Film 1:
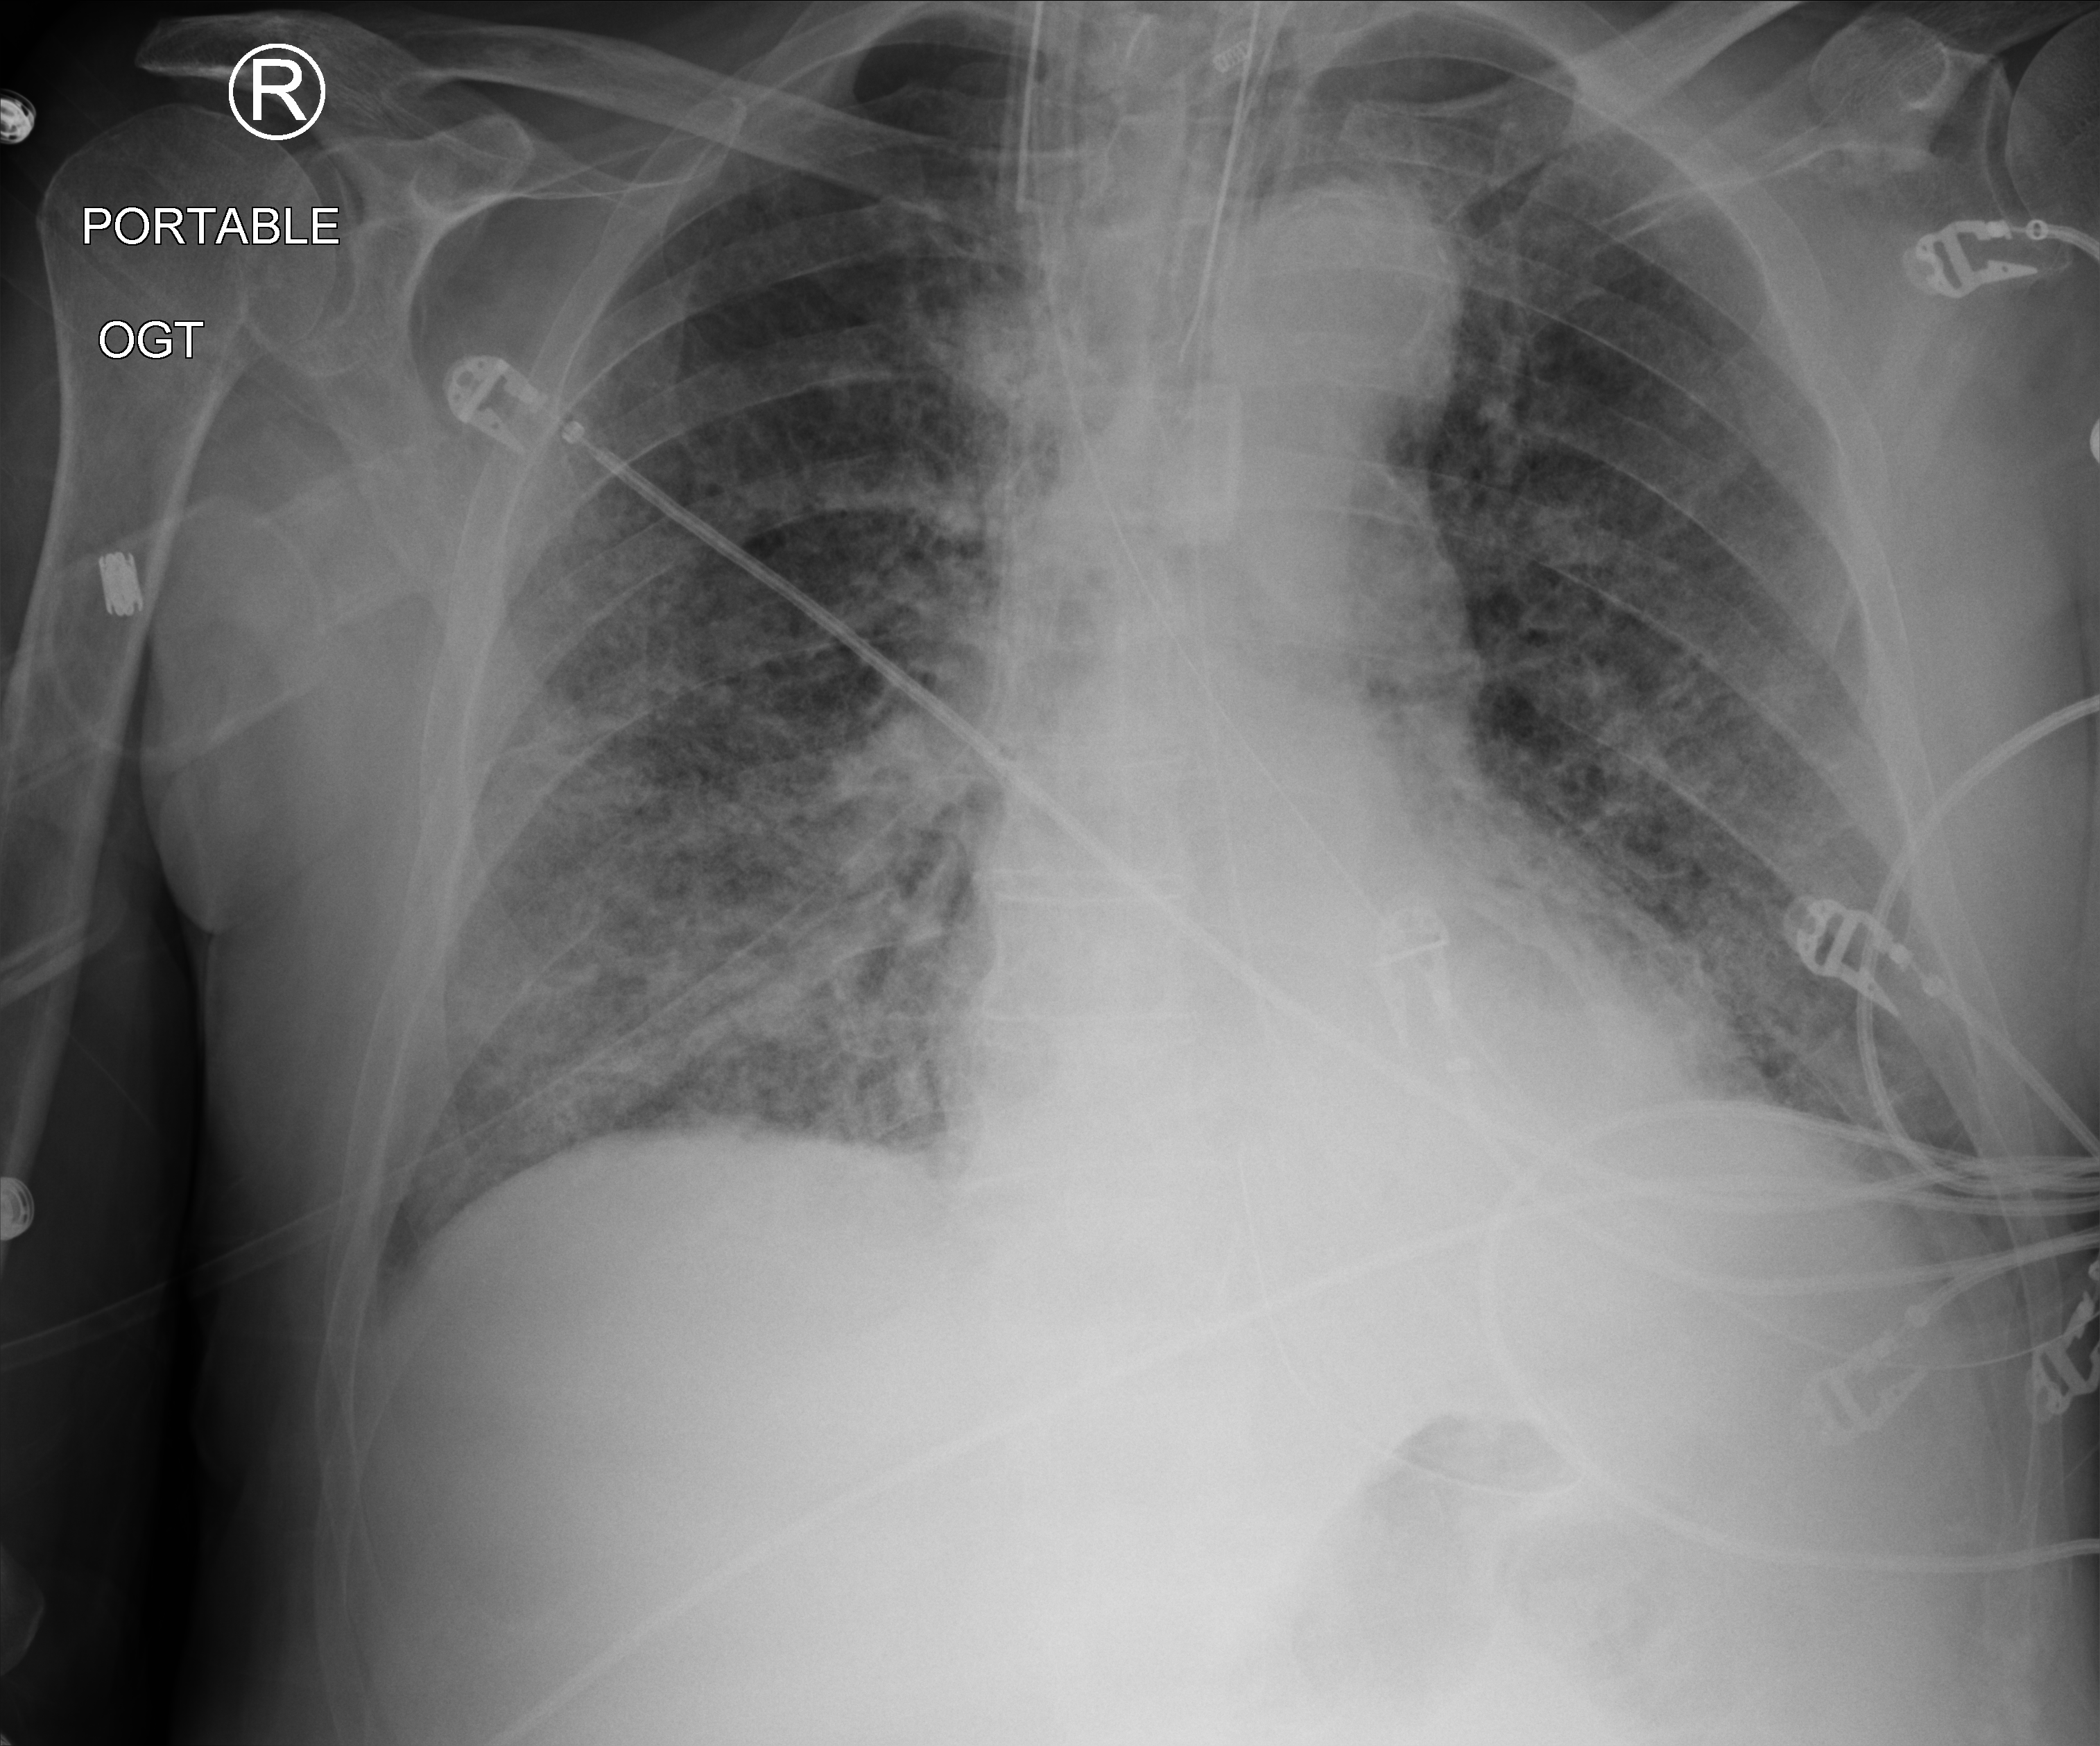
Frontal chest film.
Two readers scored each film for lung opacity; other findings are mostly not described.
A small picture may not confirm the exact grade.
Right lung: one reader saw mixed opacity, mostly ground-glass, involving over 75%; the other saw ground-glass opacity, involving 51–75%. Left lung: ground-glass opacity, involving 51–100% (readers differ).
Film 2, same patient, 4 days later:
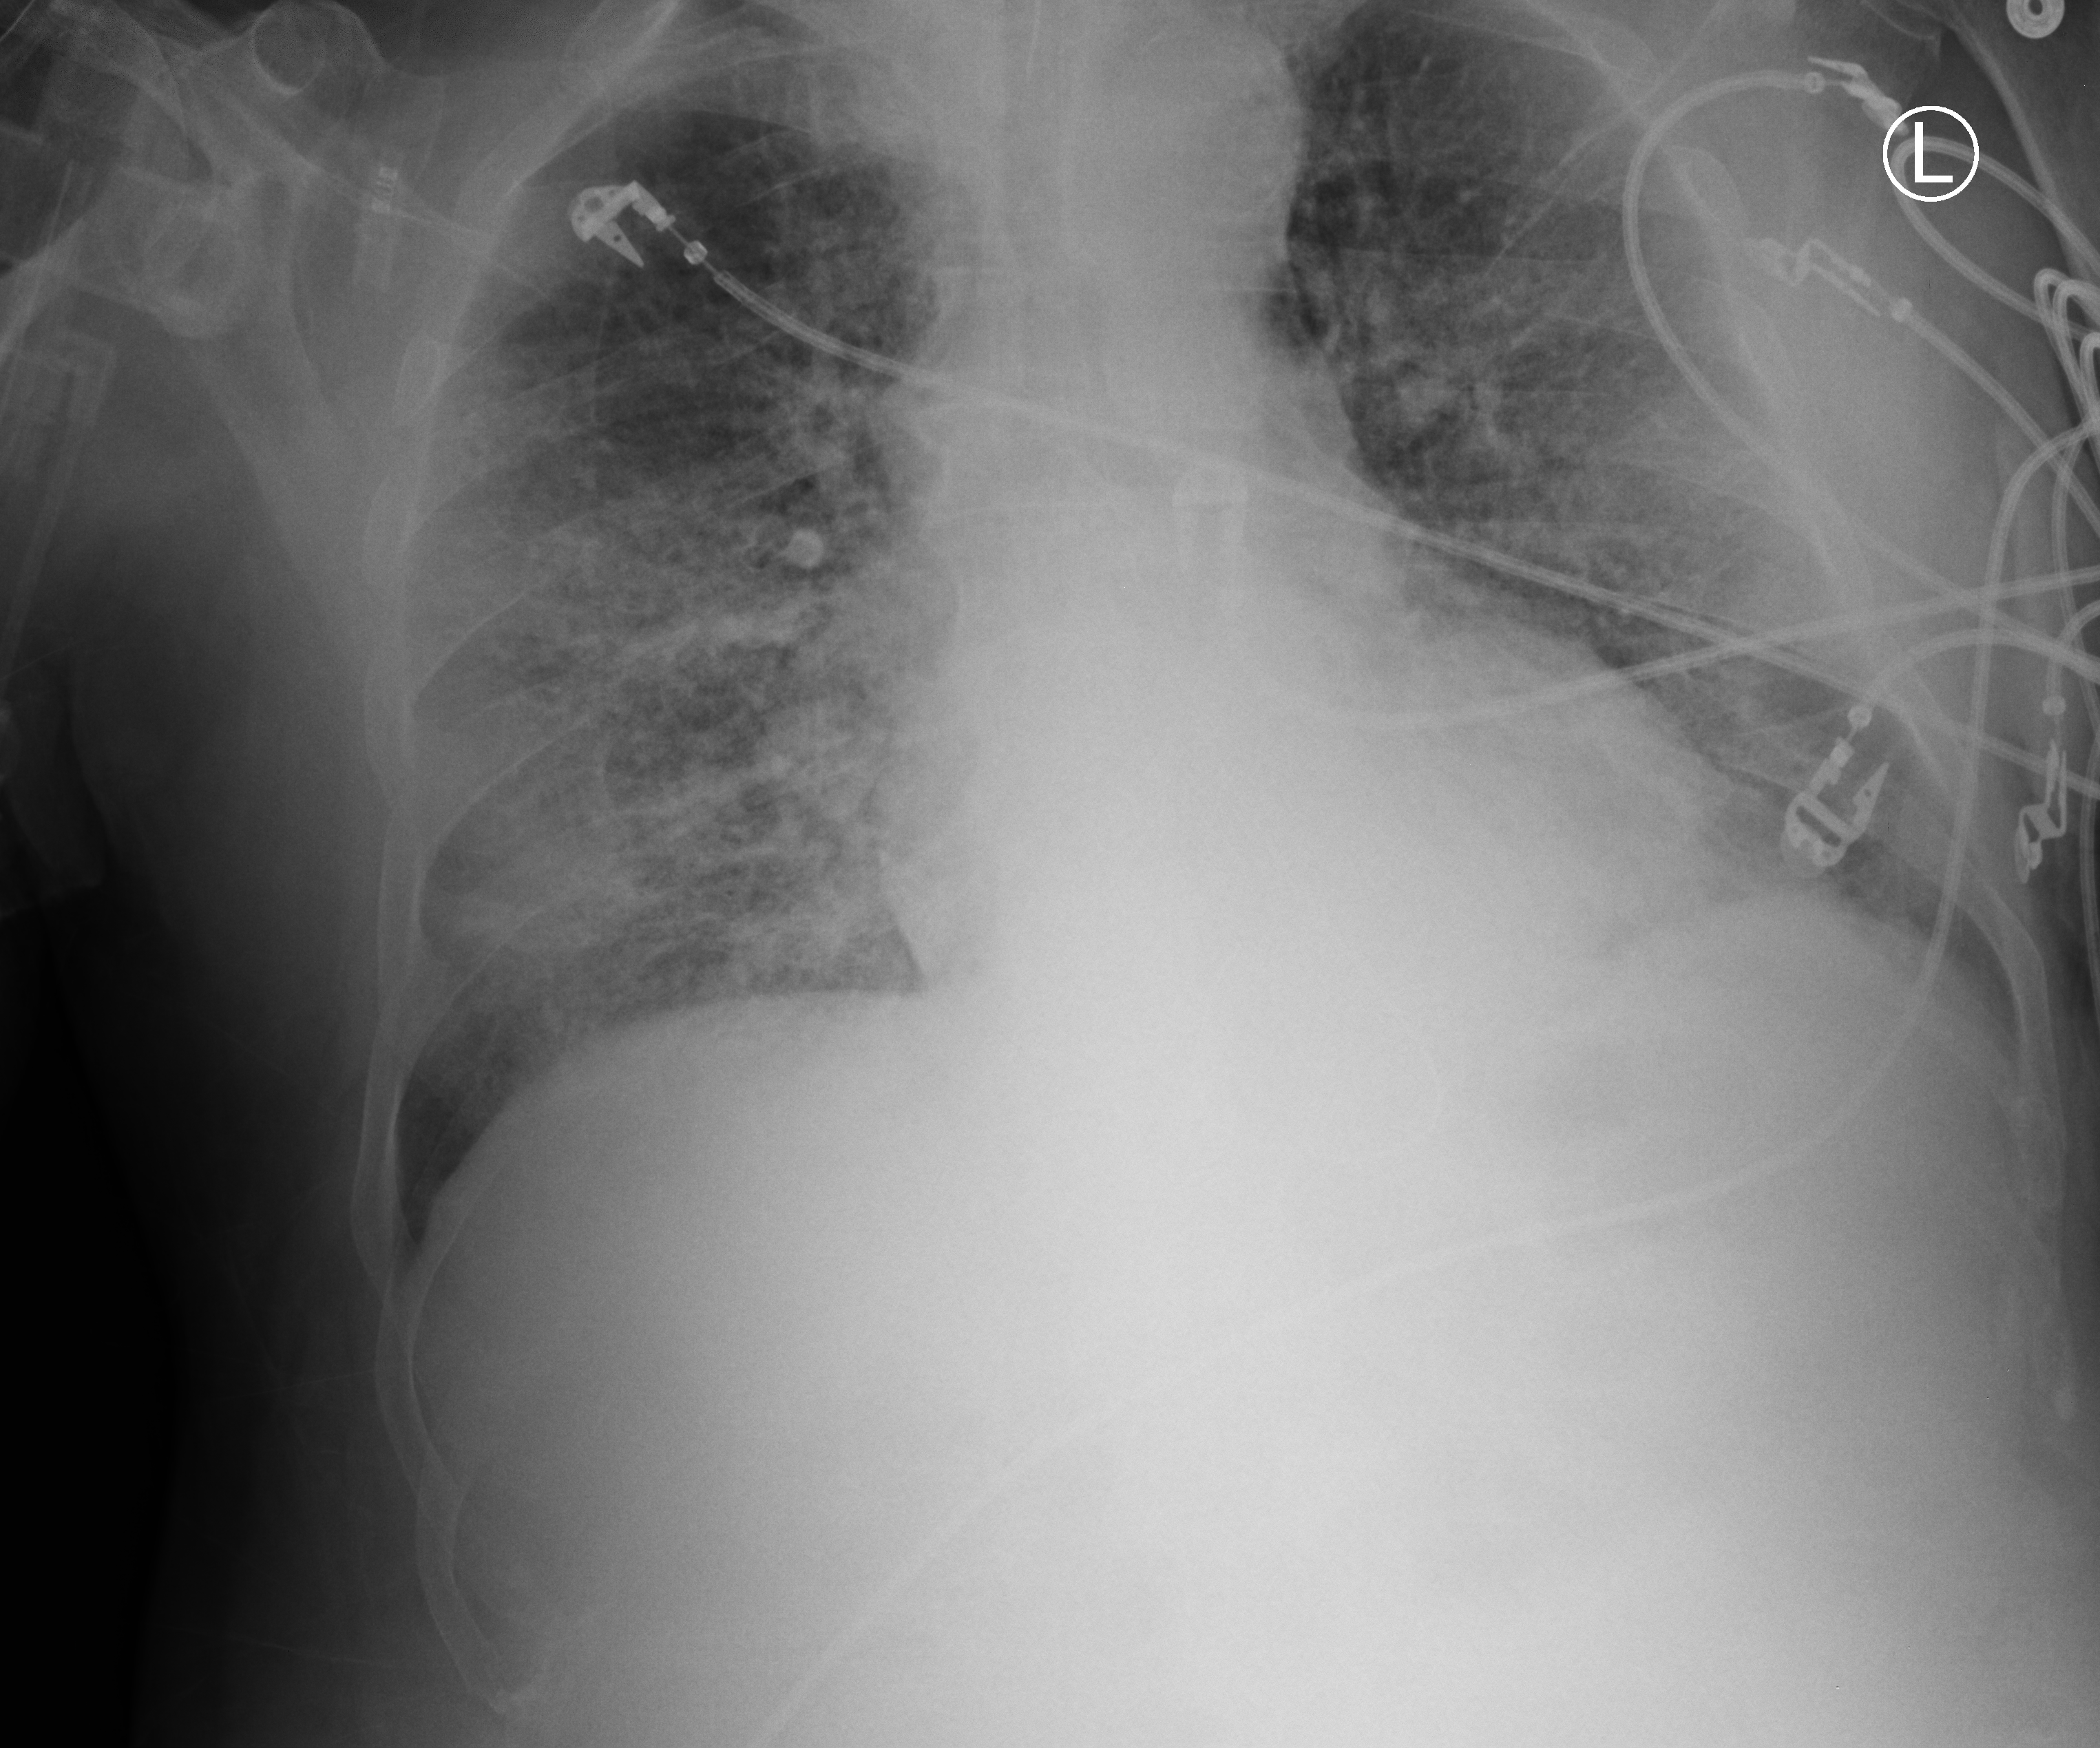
Right lung: one reader saw mixed opacity, mostly ground-glass, involving over 75%; the other saw ground-glass opacity, involving 51–75%. Left lung: ground-glass opacity, involving 51–100% (readers differ).
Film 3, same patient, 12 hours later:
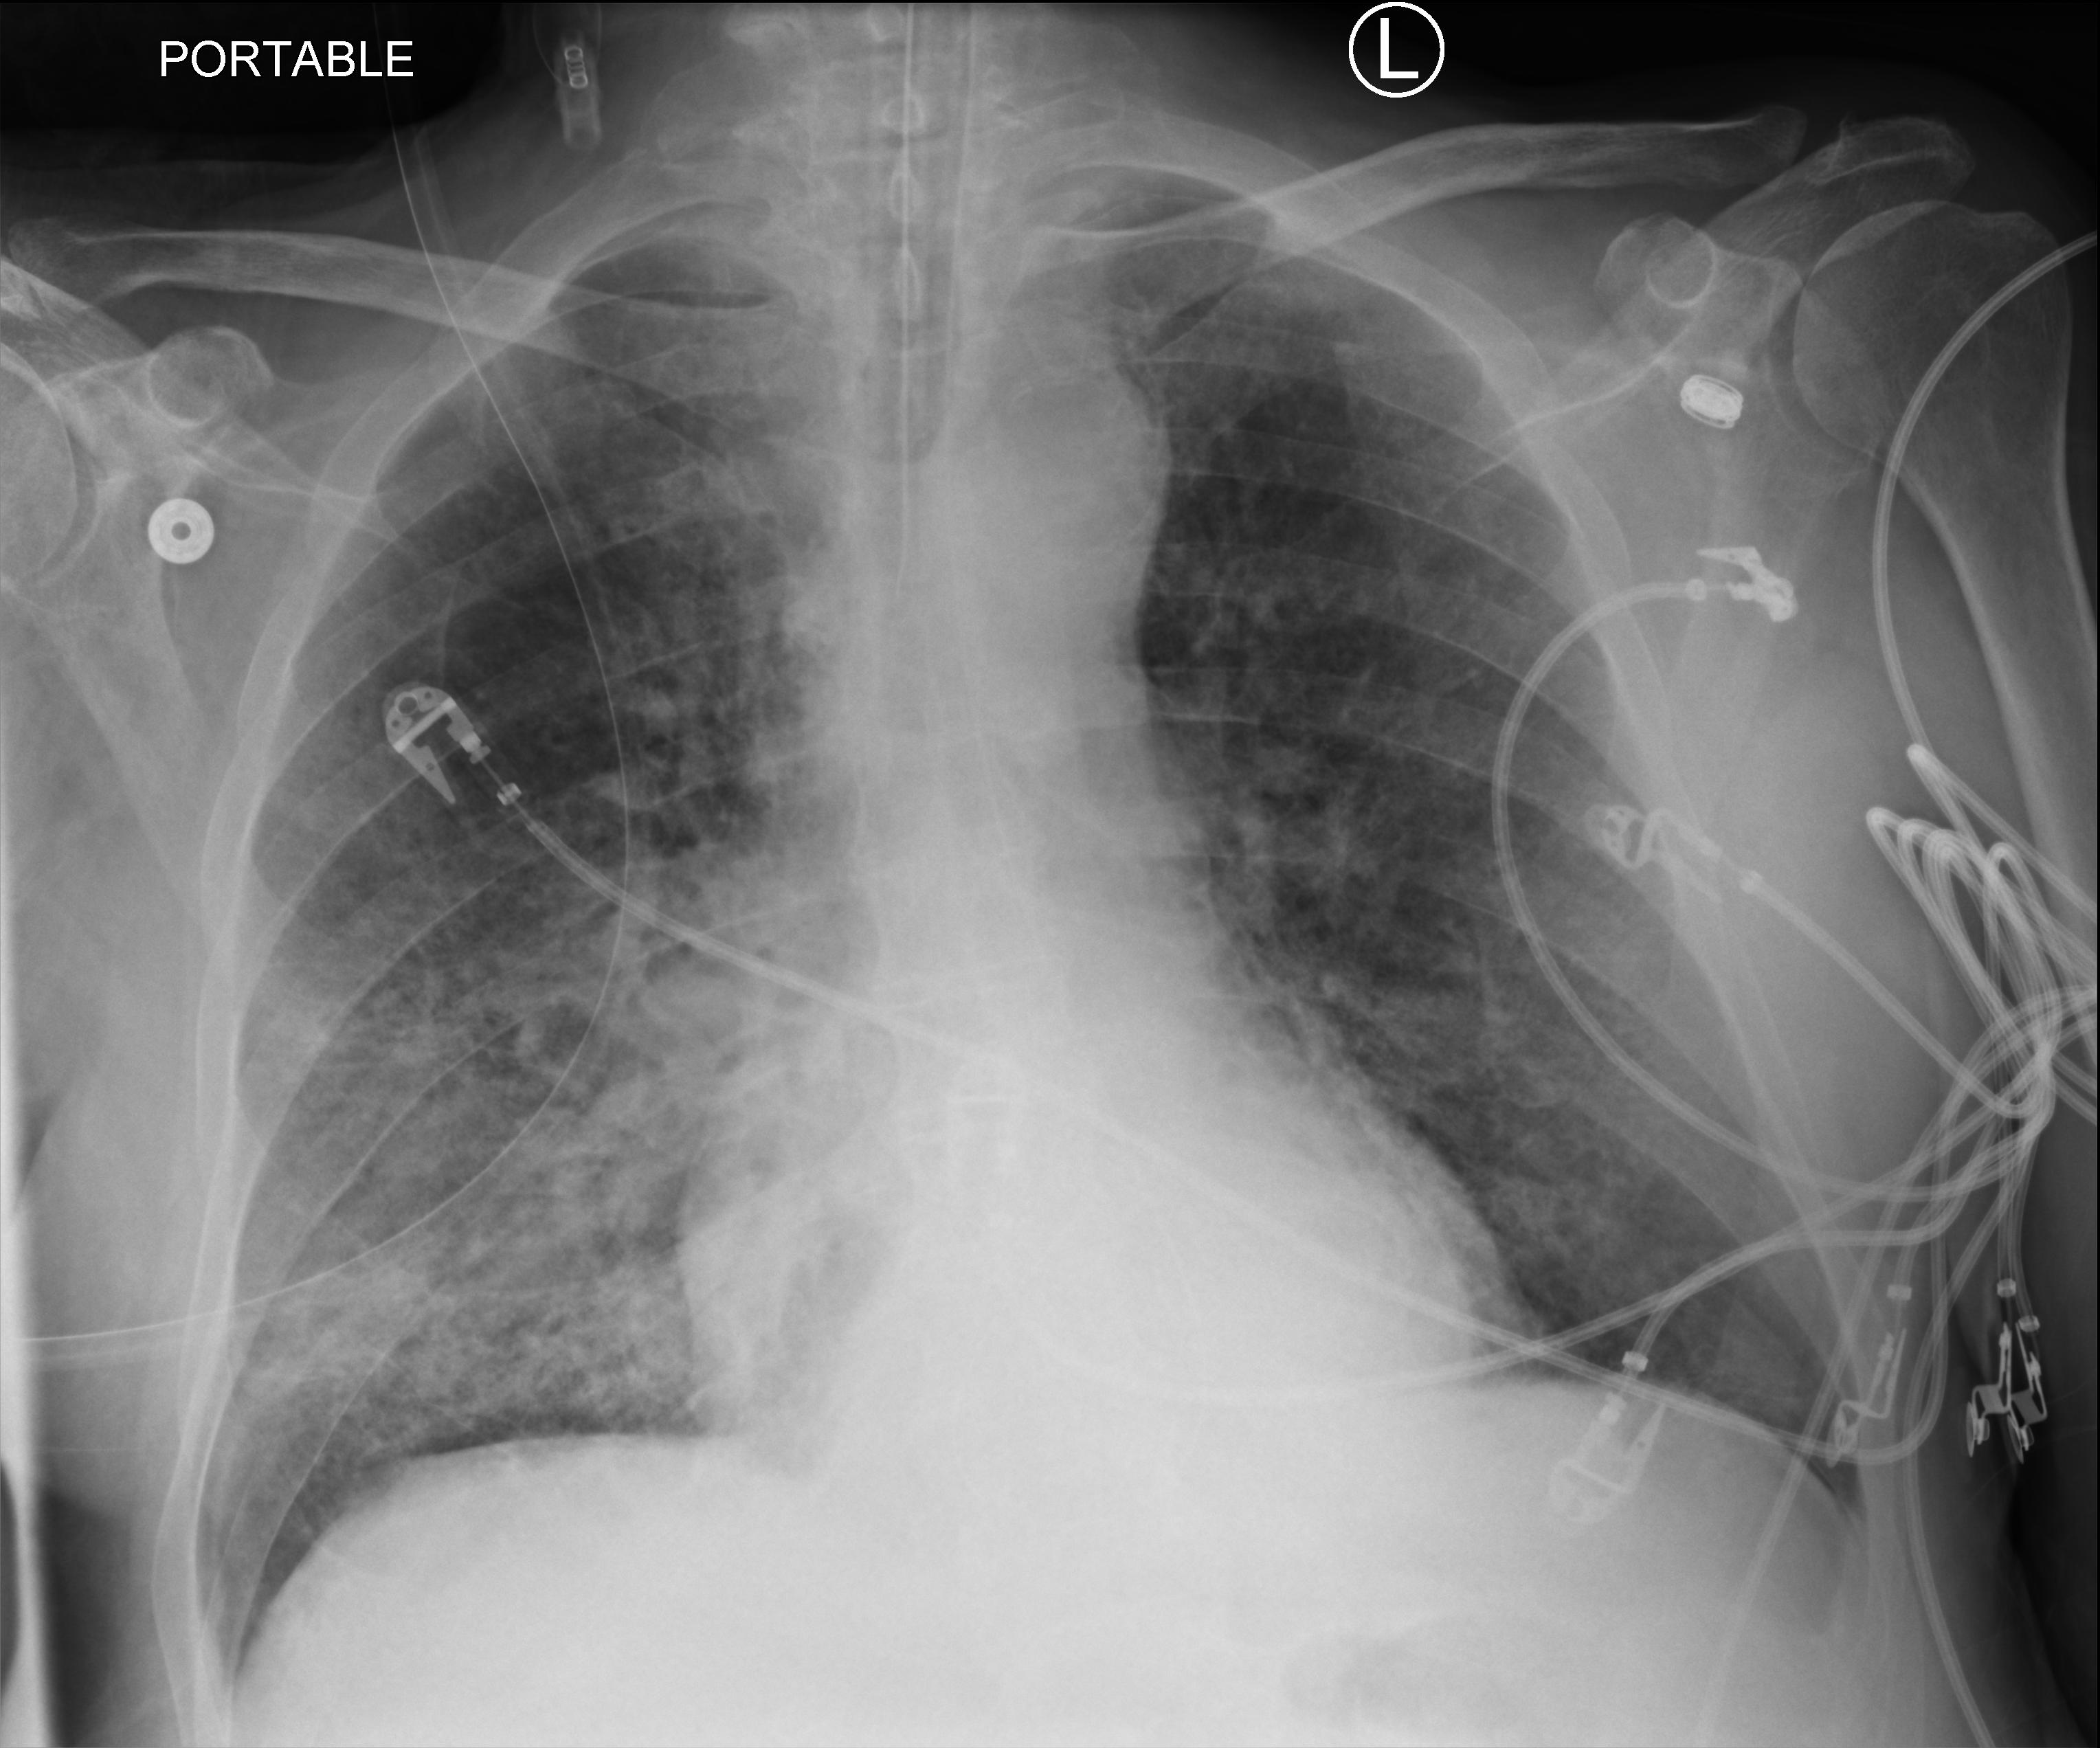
Right lung: mixed opacity, mostly ground-glass, involving 25–50%. Left lung: ground-glass opacity, involving up to 50% (readers differ).
Mean total extent fell from 7 of 8 on the first film to 3.5 on the last.